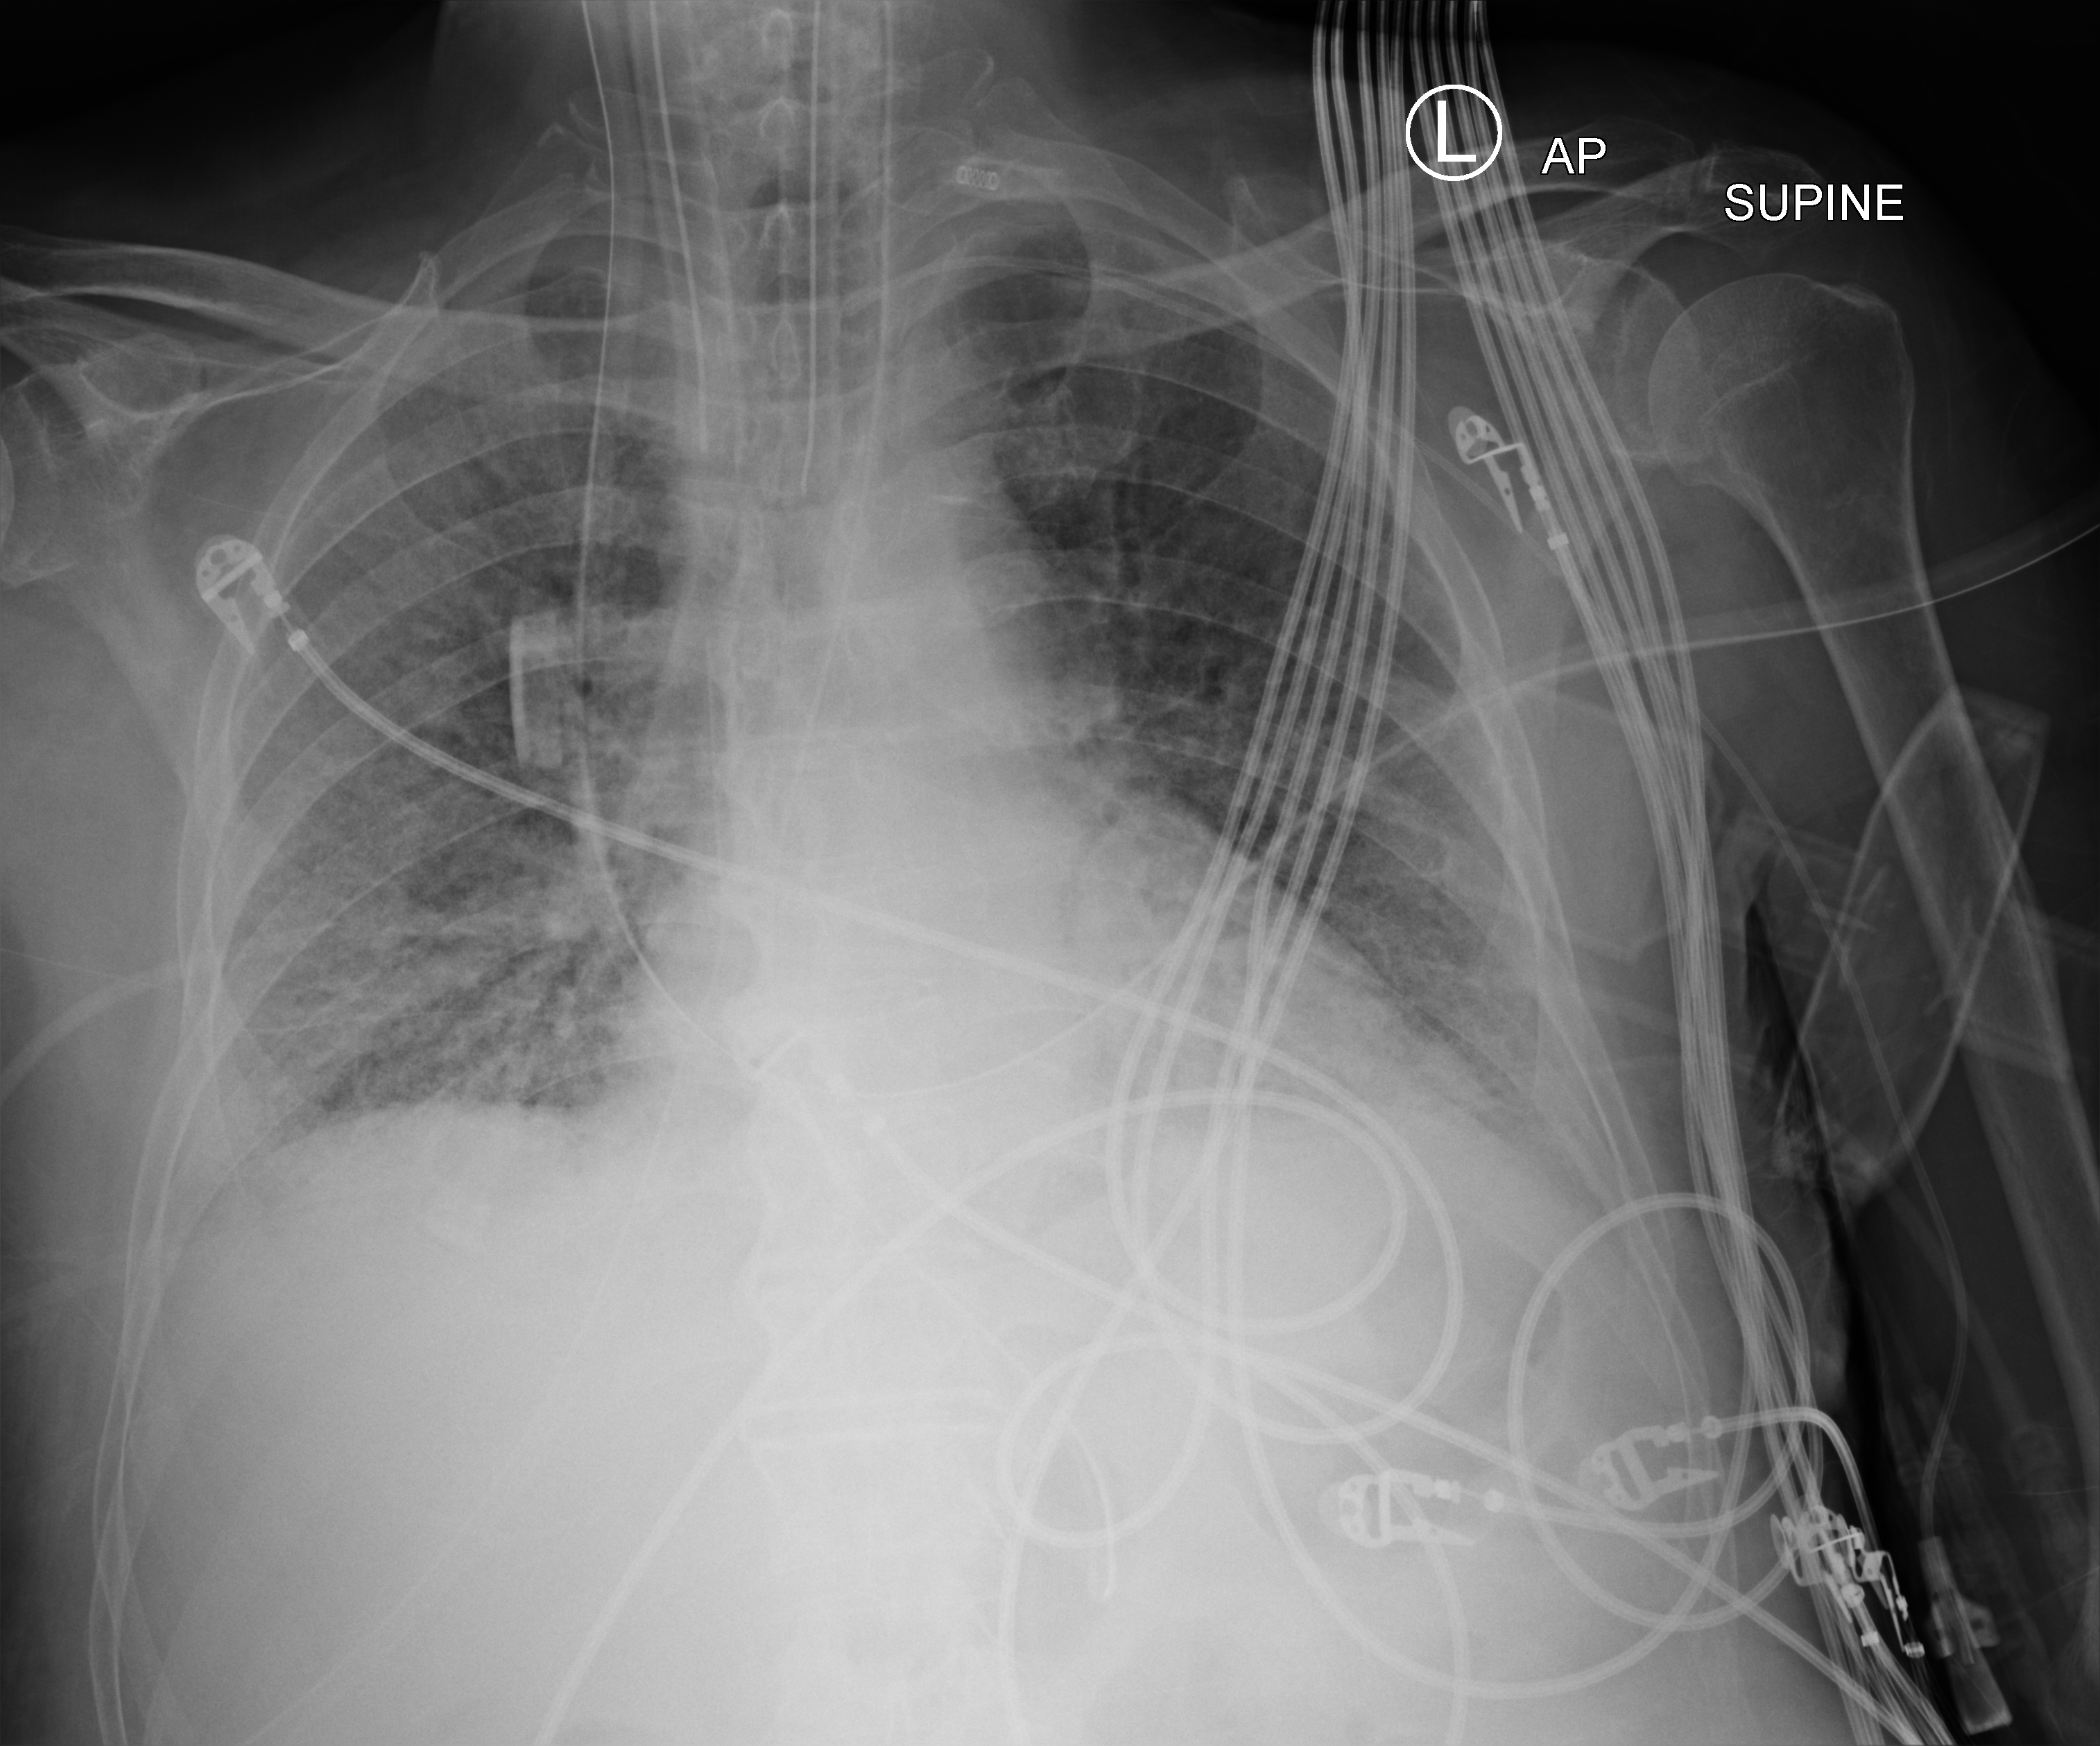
Chest X-ray, frontal view.
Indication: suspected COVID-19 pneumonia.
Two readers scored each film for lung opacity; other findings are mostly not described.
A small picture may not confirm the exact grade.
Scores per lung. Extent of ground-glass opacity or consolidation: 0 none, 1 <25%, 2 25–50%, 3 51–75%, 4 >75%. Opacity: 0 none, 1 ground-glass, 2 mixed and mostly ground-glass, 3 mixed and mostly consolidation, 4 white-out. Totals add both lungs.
{"reads": [{"right_extent": 3, "right_opacity": 2, "left_extent": 3, "left_opacity": 2}, {"right_extent": 4, "right_opacity": 2, "left_extent": 4, "left_opacity": 2}]}